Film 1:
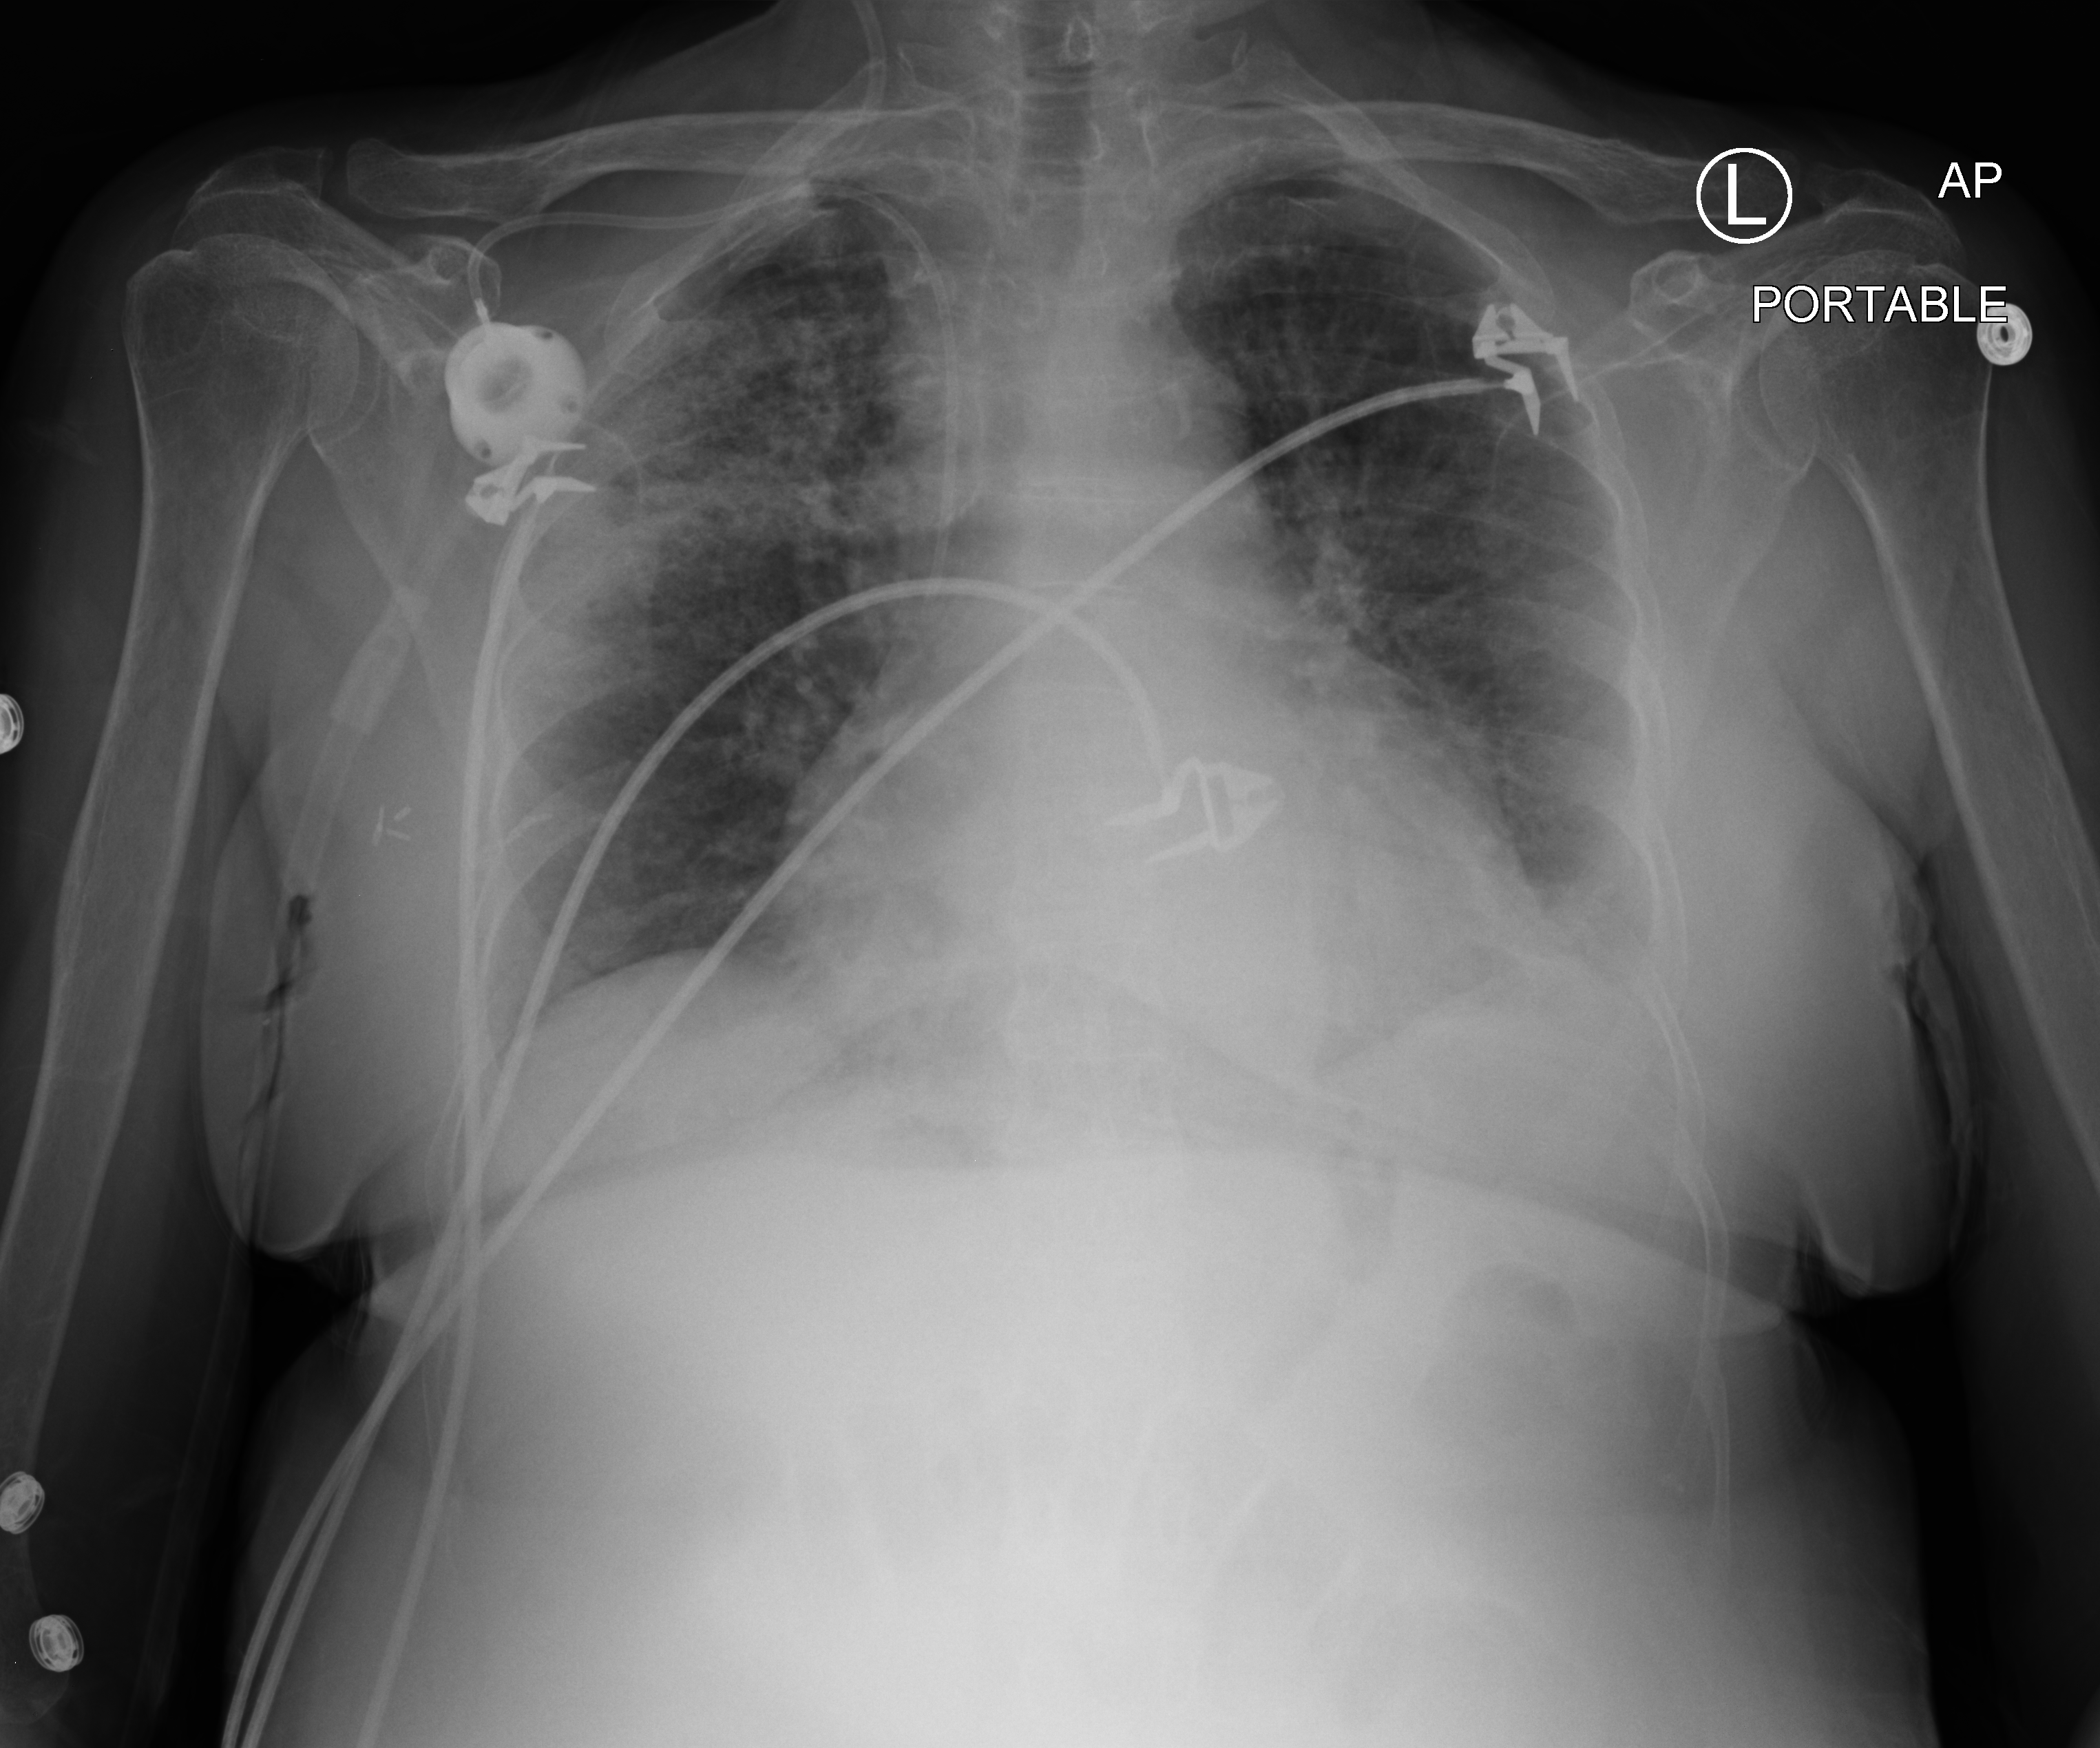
Frontal chest radiograph.
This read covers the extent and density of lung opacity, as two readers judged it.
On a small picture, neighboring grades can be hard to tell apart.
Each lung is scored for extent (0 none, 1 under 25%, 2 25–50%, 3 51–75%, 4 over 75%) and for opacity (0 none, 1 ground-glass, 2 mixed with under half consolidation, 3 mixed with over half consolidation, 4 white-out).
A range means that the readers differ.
Right lung extent 2, opacity 2; left lung extent 1, opacity 1–2. Mean totals: extent 3 of 8, opacity 3.5 of 8.
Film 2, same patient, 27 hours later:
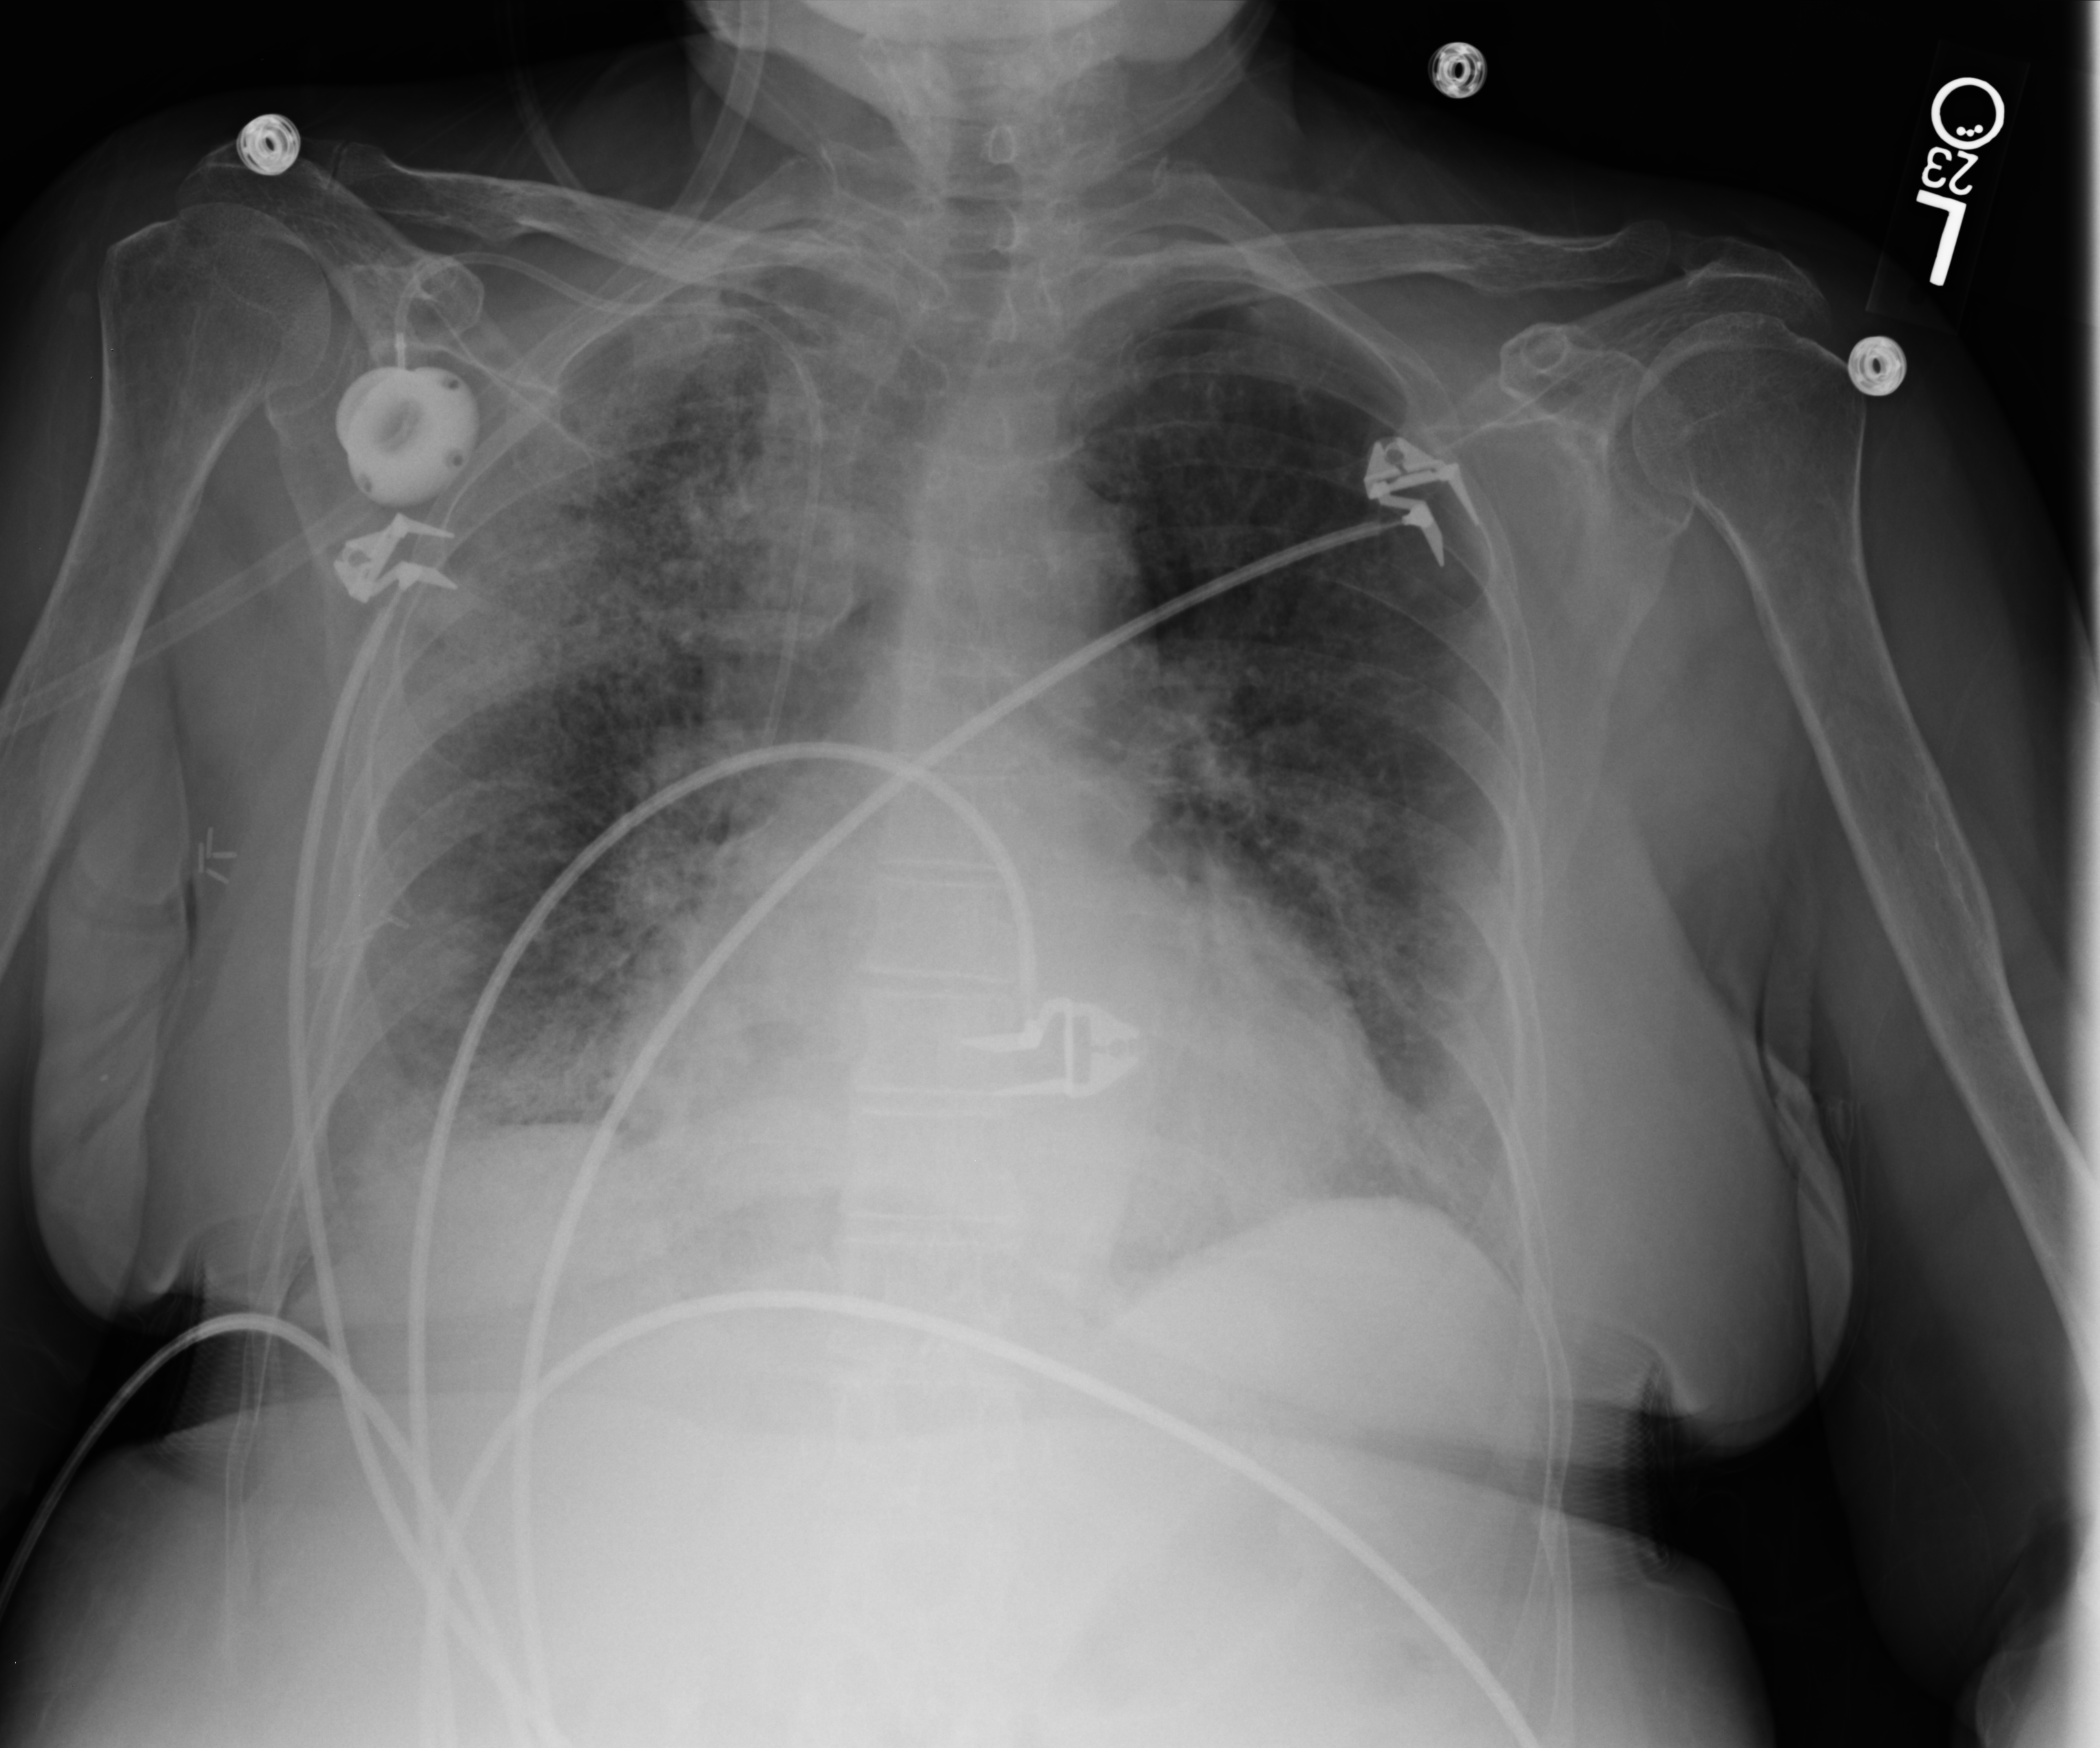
Right lung extent 4, opacity 2–3; left lung extent 2, opacity 1–2. Mean totals: extent 6 of 8, opacity 4 of 8.
Mean total extent rose from 3 of 8 on the first film to 6 on the last.